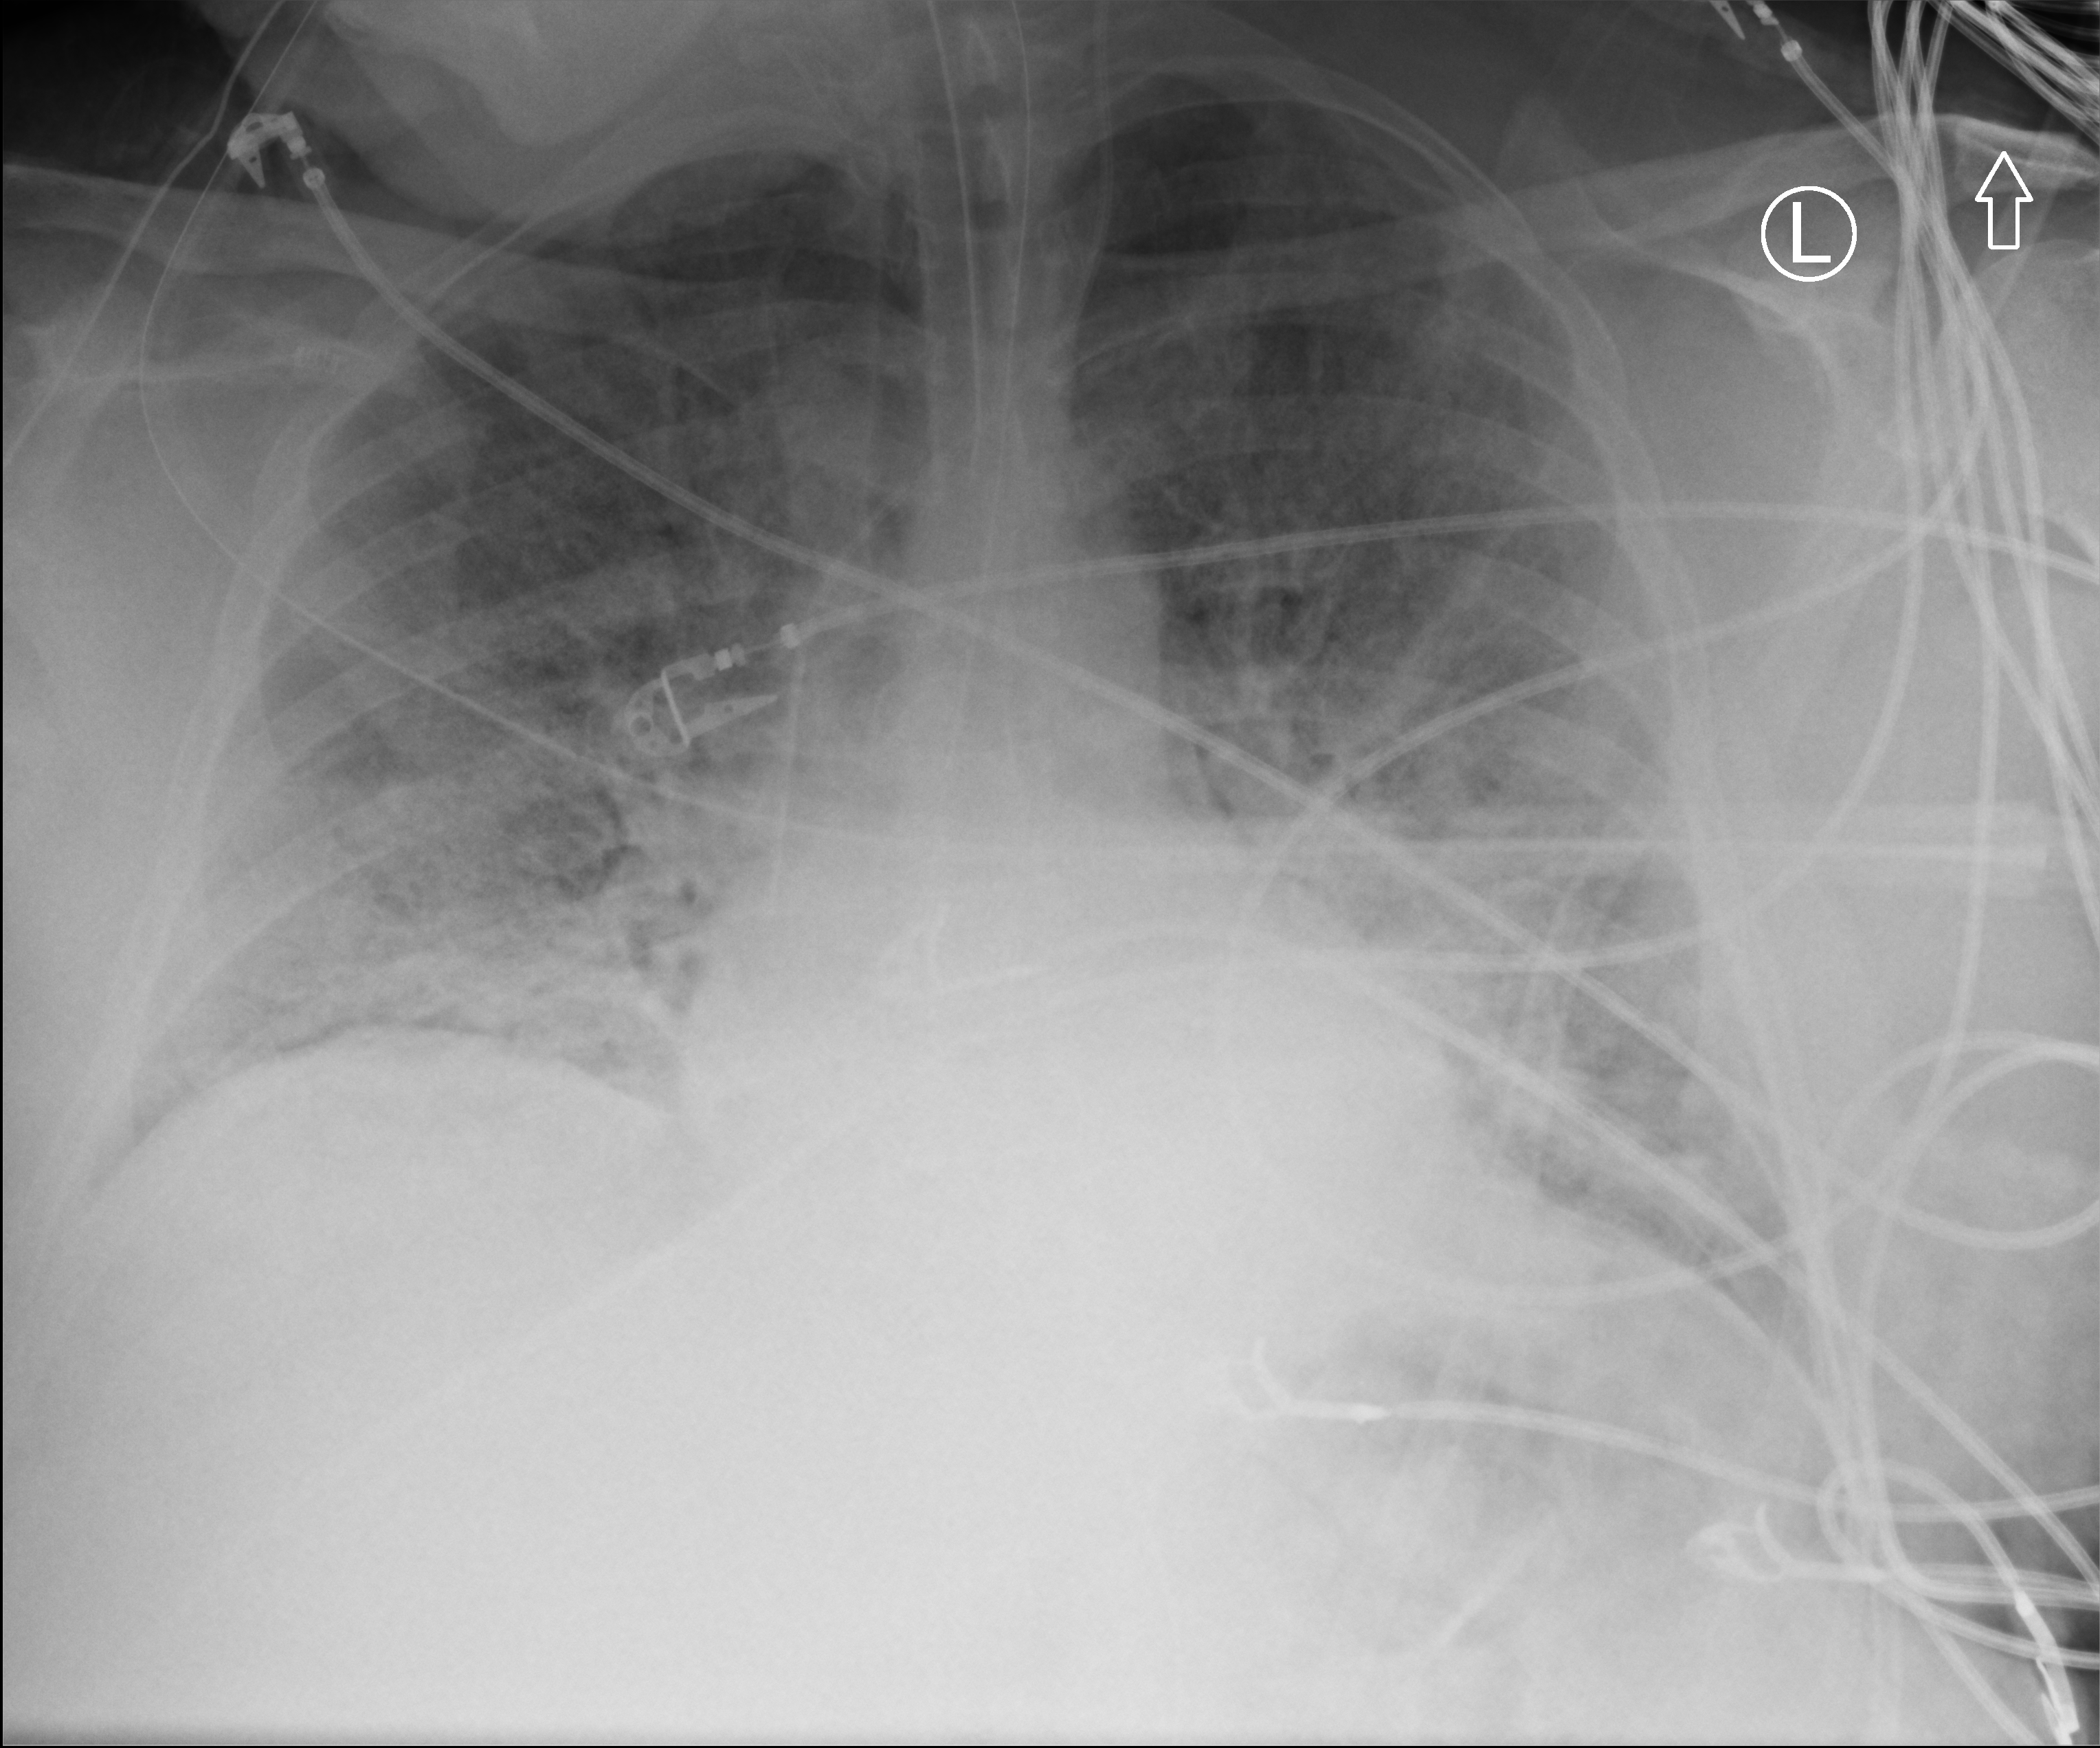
Frontal chest film.
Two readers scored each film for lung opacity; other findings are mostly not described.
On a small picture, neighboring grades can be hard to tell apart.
Right lung: mixed opacity, mostly ground-glass, involving 51–75%. Left lung: mixed opacity, mostly ground-glass, involving 51–75%.